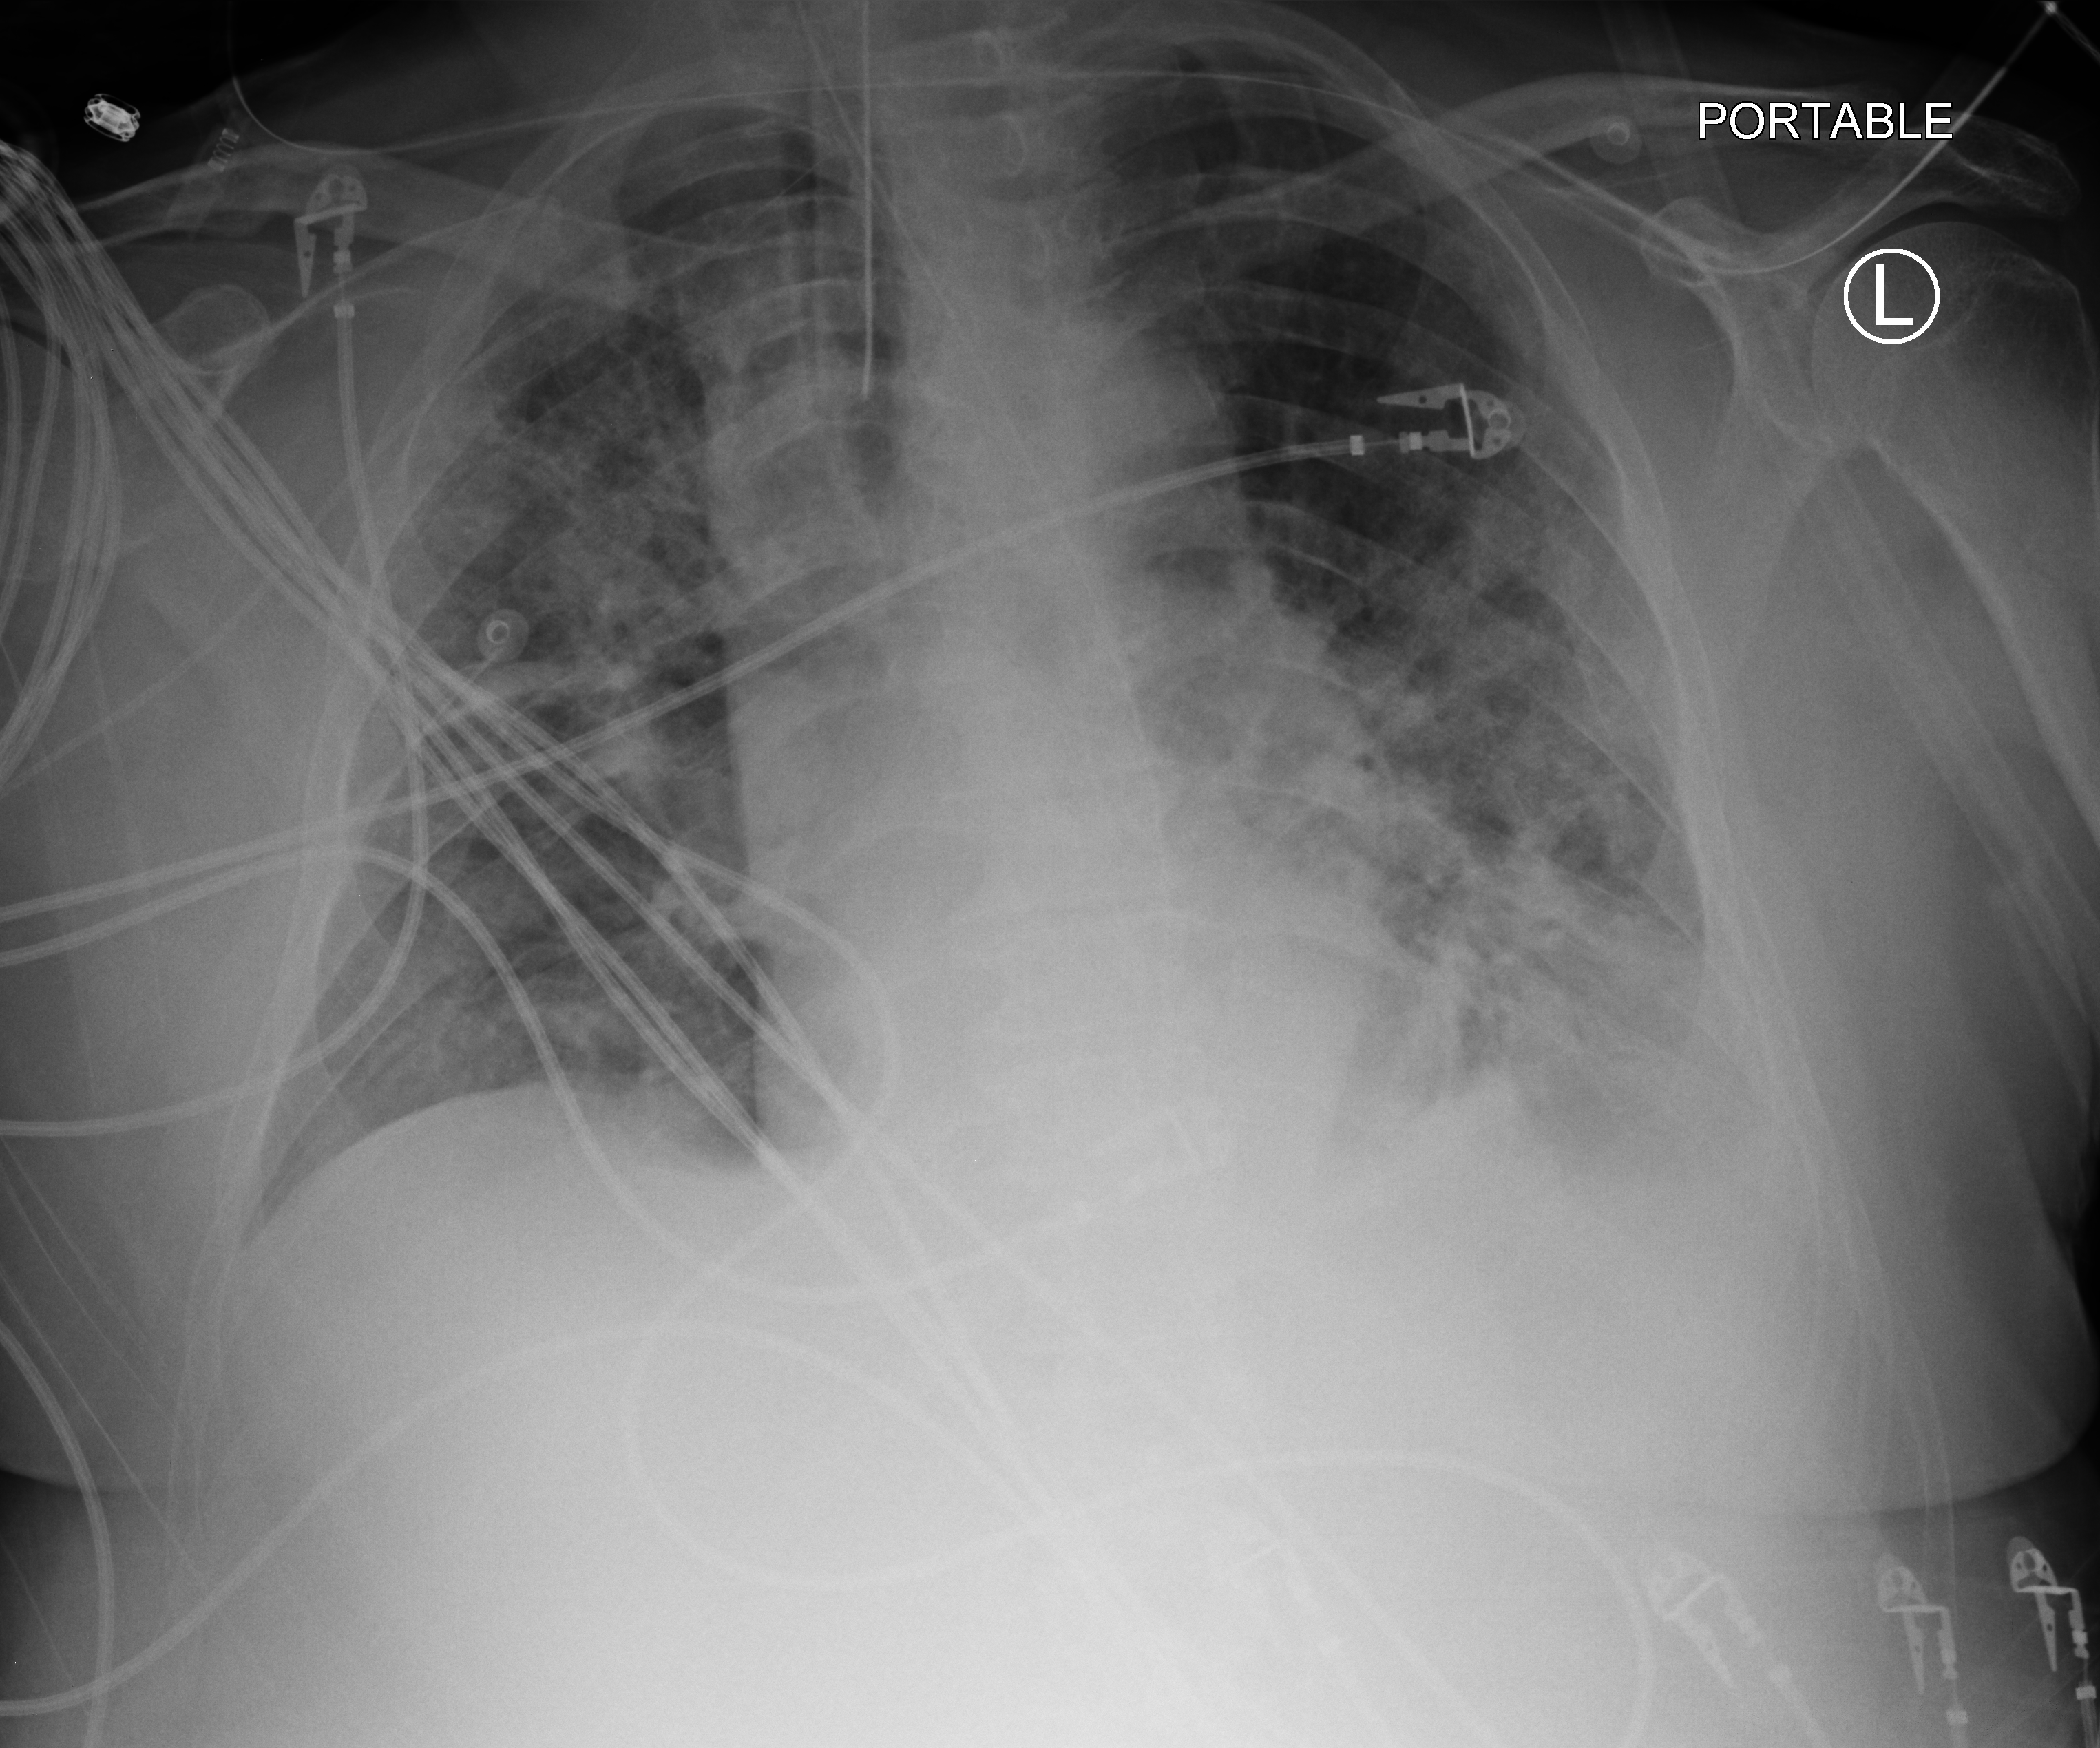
Frontal chest film.
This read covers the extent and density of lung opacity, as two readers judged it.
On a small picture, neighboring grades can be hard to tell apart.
Right lung: mixed opacity, mostly consolidation, involving over 75%. Left lung: mixed opacity, mostly consolidation, involving 51–75%.